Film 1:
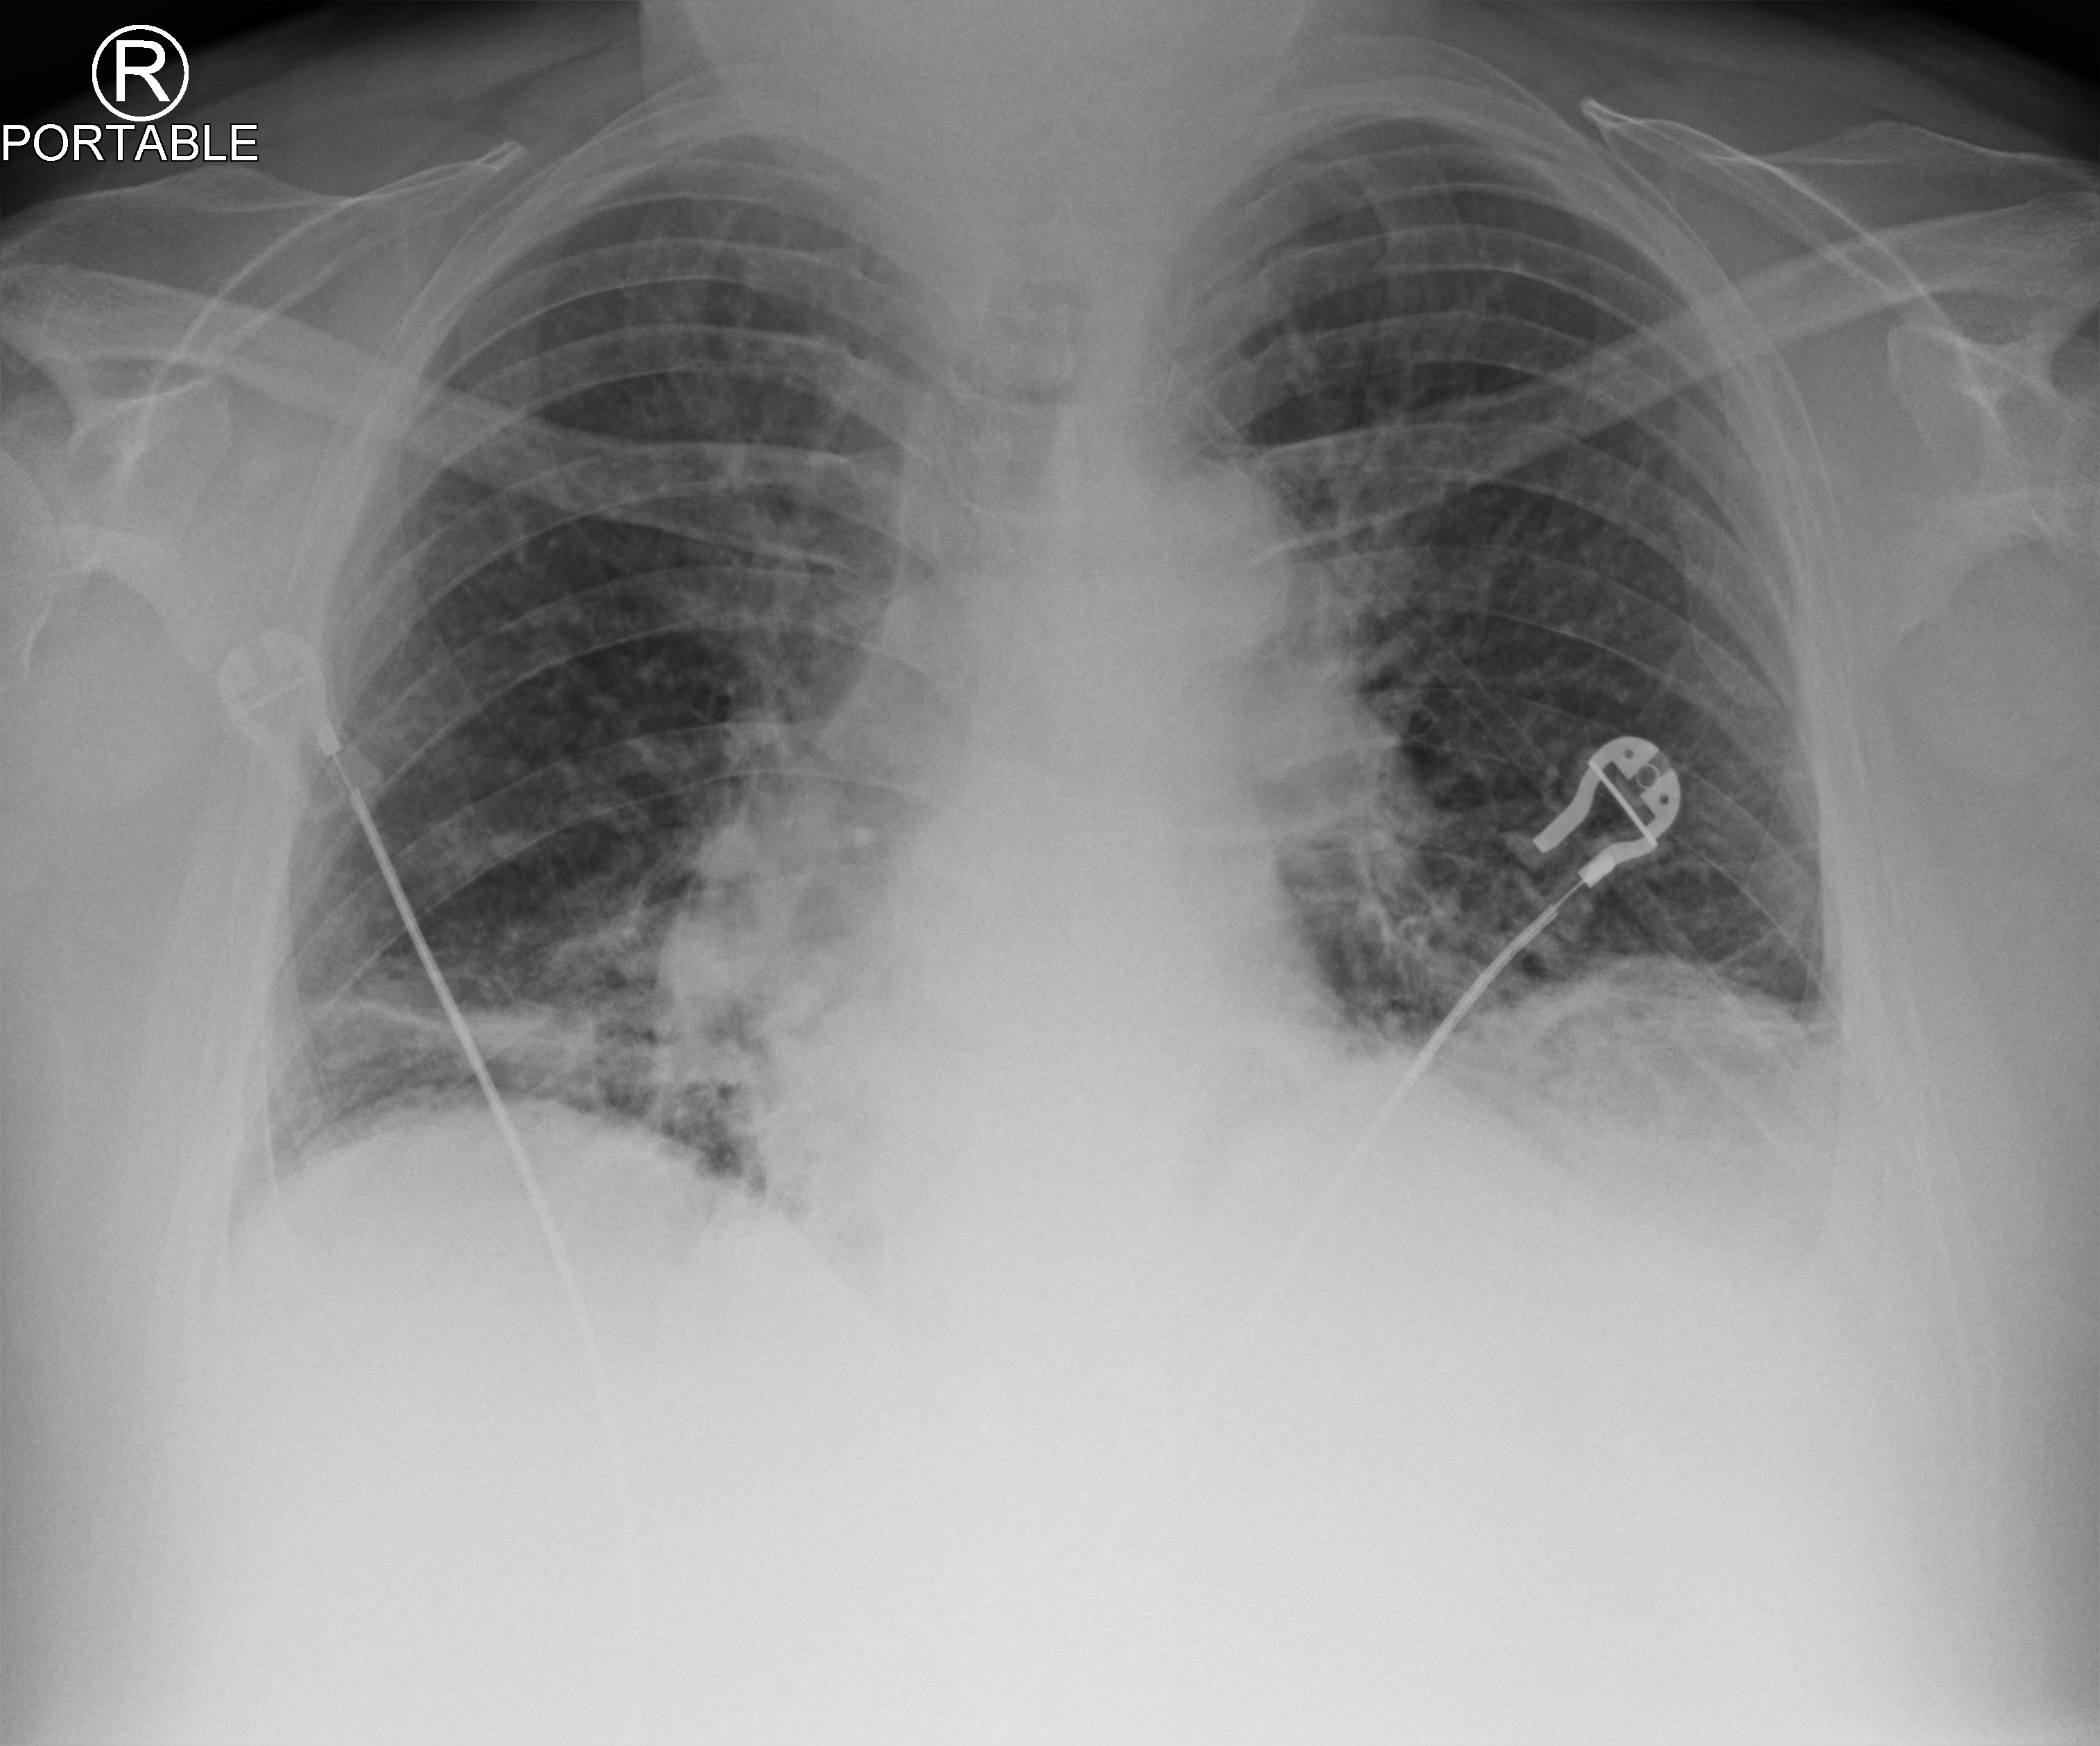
Chest X-ray, frontal view.
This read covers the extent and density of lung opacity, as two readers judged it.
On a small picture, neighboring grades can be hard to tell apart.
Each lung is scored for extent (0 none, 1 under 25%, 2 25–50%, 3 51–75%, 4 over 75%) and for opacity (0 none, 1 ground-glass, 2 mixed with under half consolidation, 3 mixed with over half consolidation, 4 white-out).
Reader 1: extent right 1, left 1 (total 2); opacity right 2, left 2 (total 4).
Reader 2: extent right 1, left 1 (total 2); opacity right 2, left 2 (total 4).
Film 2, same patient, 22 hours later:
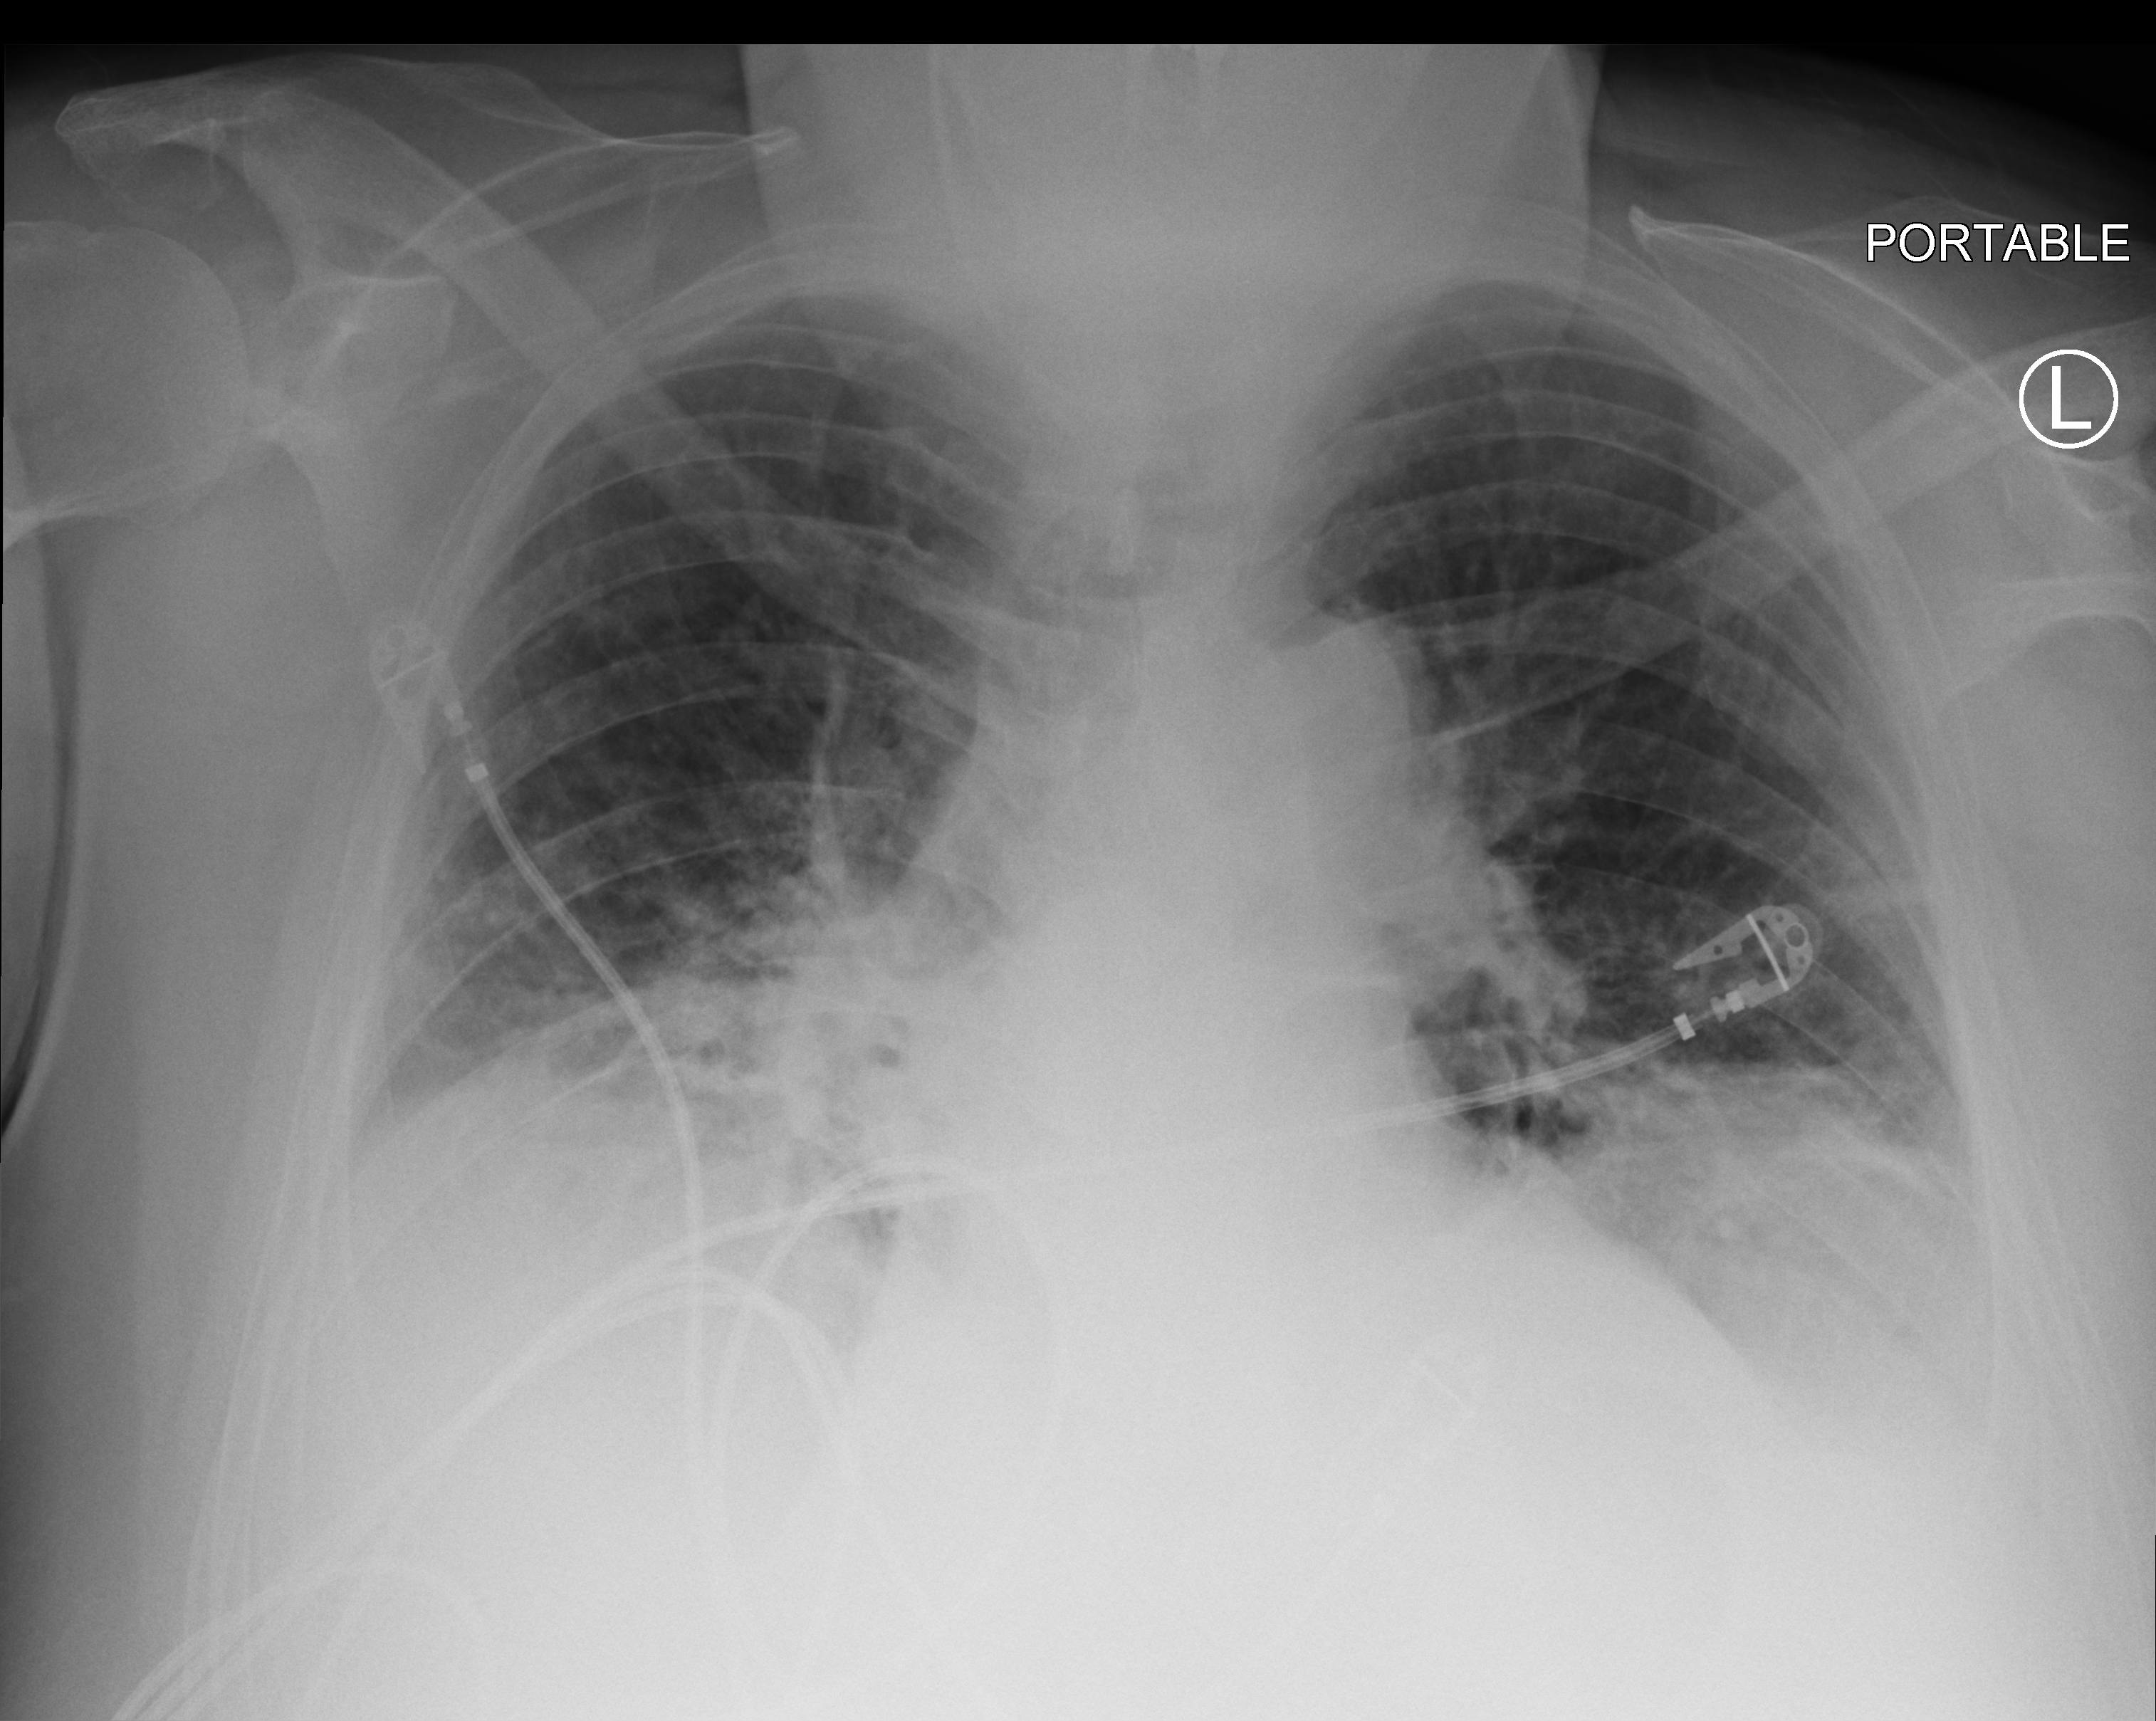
Reader 1: extent right 2, left 1 (total 3); opacity right 2, left 2 (total 4).
Reader 2: extent right 1, left 1 (total 2); opacity right 2, left 2 (total 4).
Mean total extent rose from 2 of 8 on the first film to 2.5 on the last.